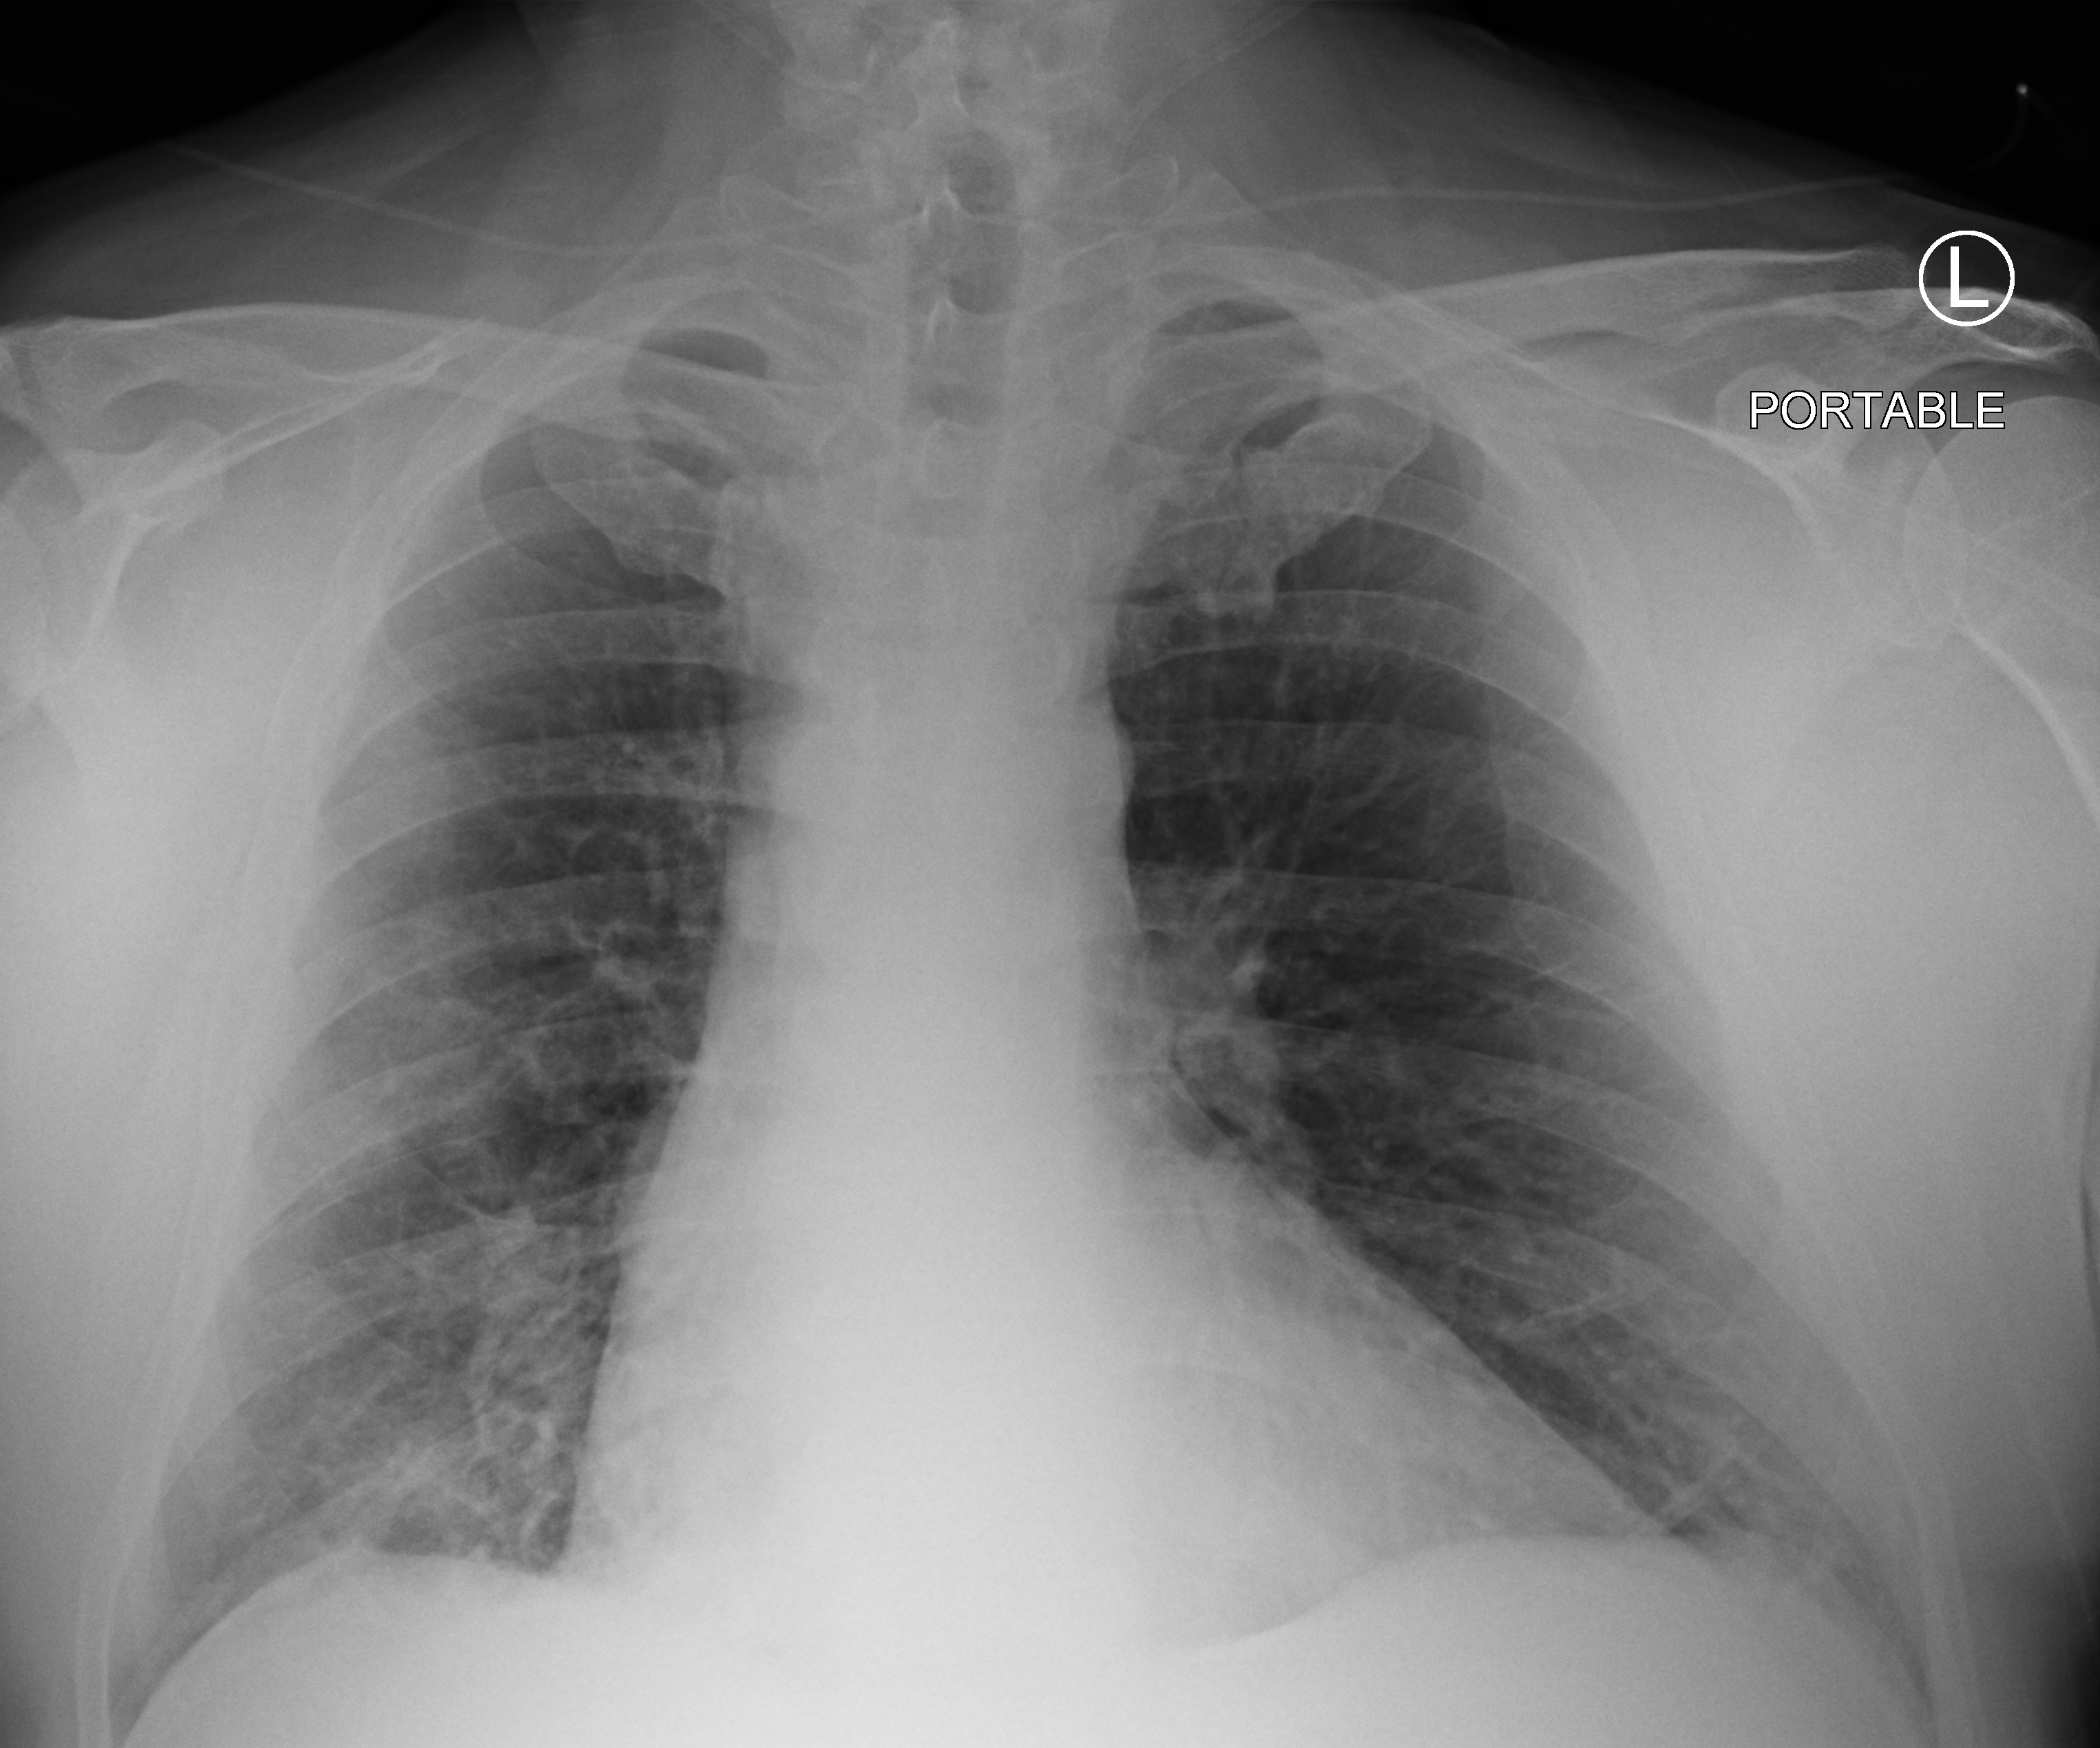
Chest X-ray, frontal view.
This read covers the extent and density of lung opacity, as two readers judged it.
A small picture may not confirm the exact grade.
Right lung: one reader saw ground-glass opacity, involving under 25%; the other saw mixed opacity, mostly ground-glass, involving under 25%. Left lung: clear to one reader; ground-glass opacity involving under 25% to the other.